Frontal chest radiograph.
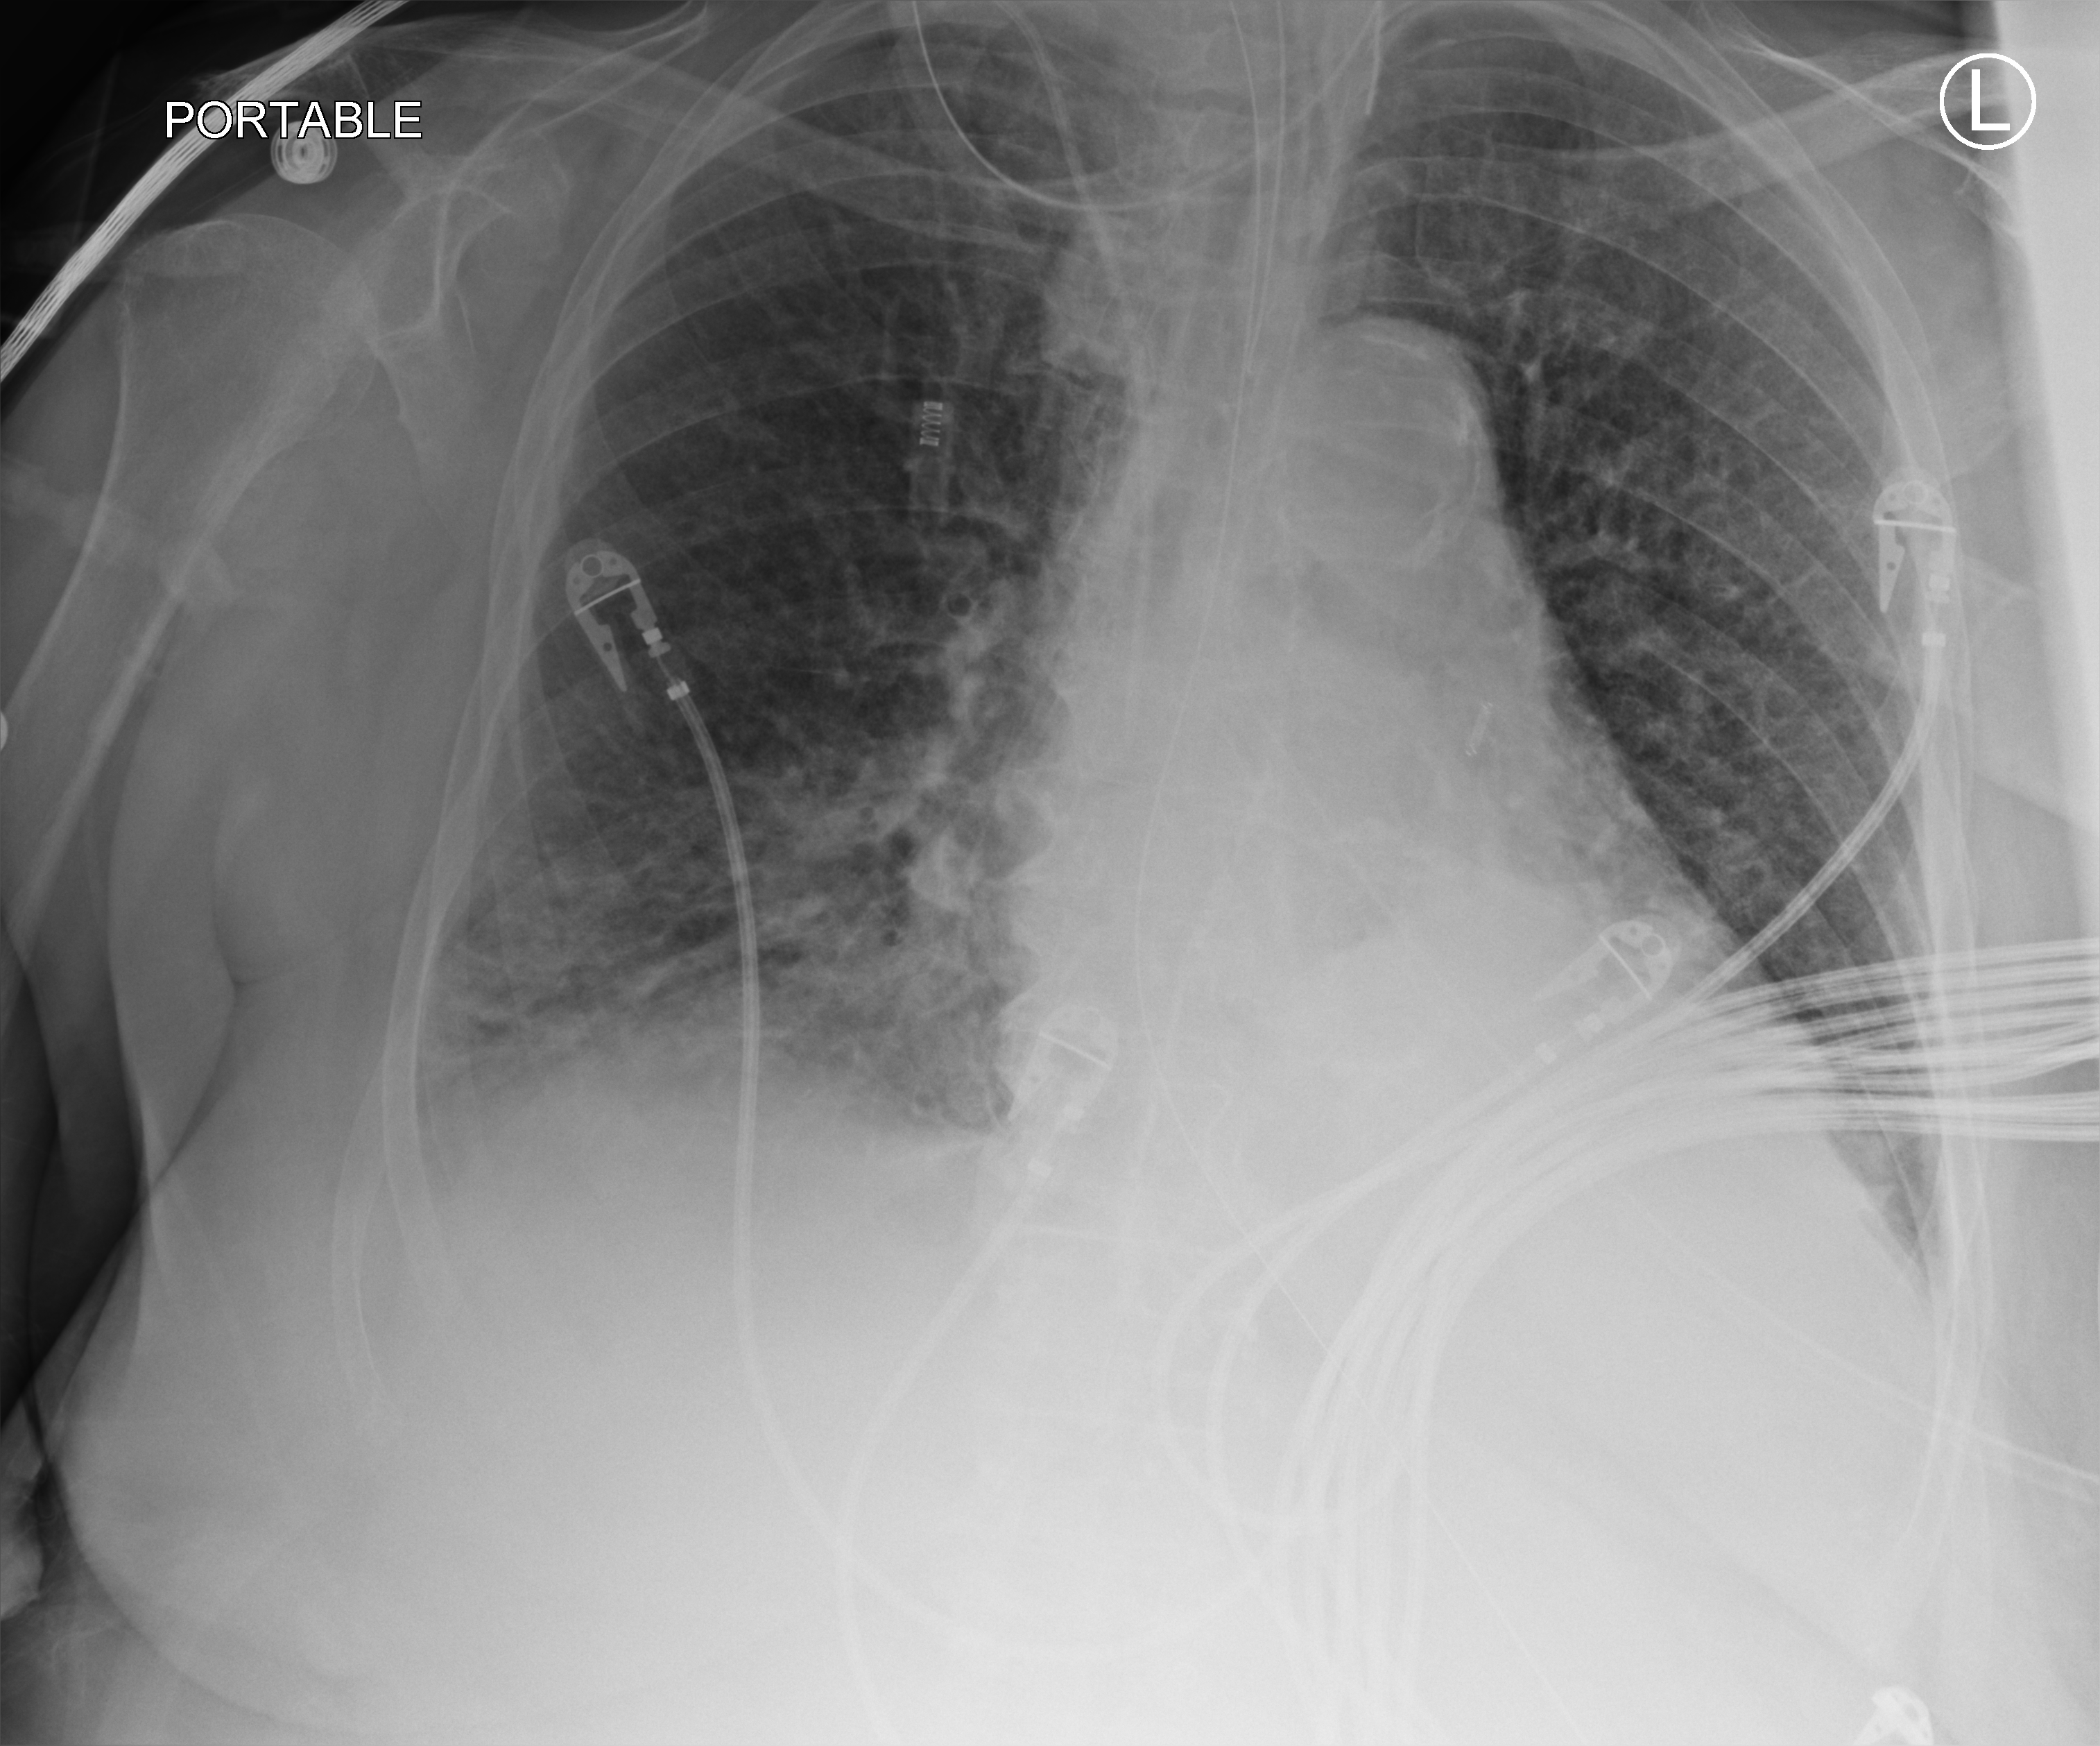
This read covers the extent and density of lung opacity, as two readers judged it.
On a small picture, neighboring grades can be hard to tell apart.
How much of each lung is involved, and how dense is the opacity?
Right lung: one reader saw ground-glass opacity, involving 25–50%; the other saw mixed opacity, mostly ground-glass, involving 25–50%. Left lung: one reader saw ground-glass opacity, involving under 25%; the other saw mixed opacity, mostly ground-glass, involving 25–50%.
Note: possible atelectasis at the left base.